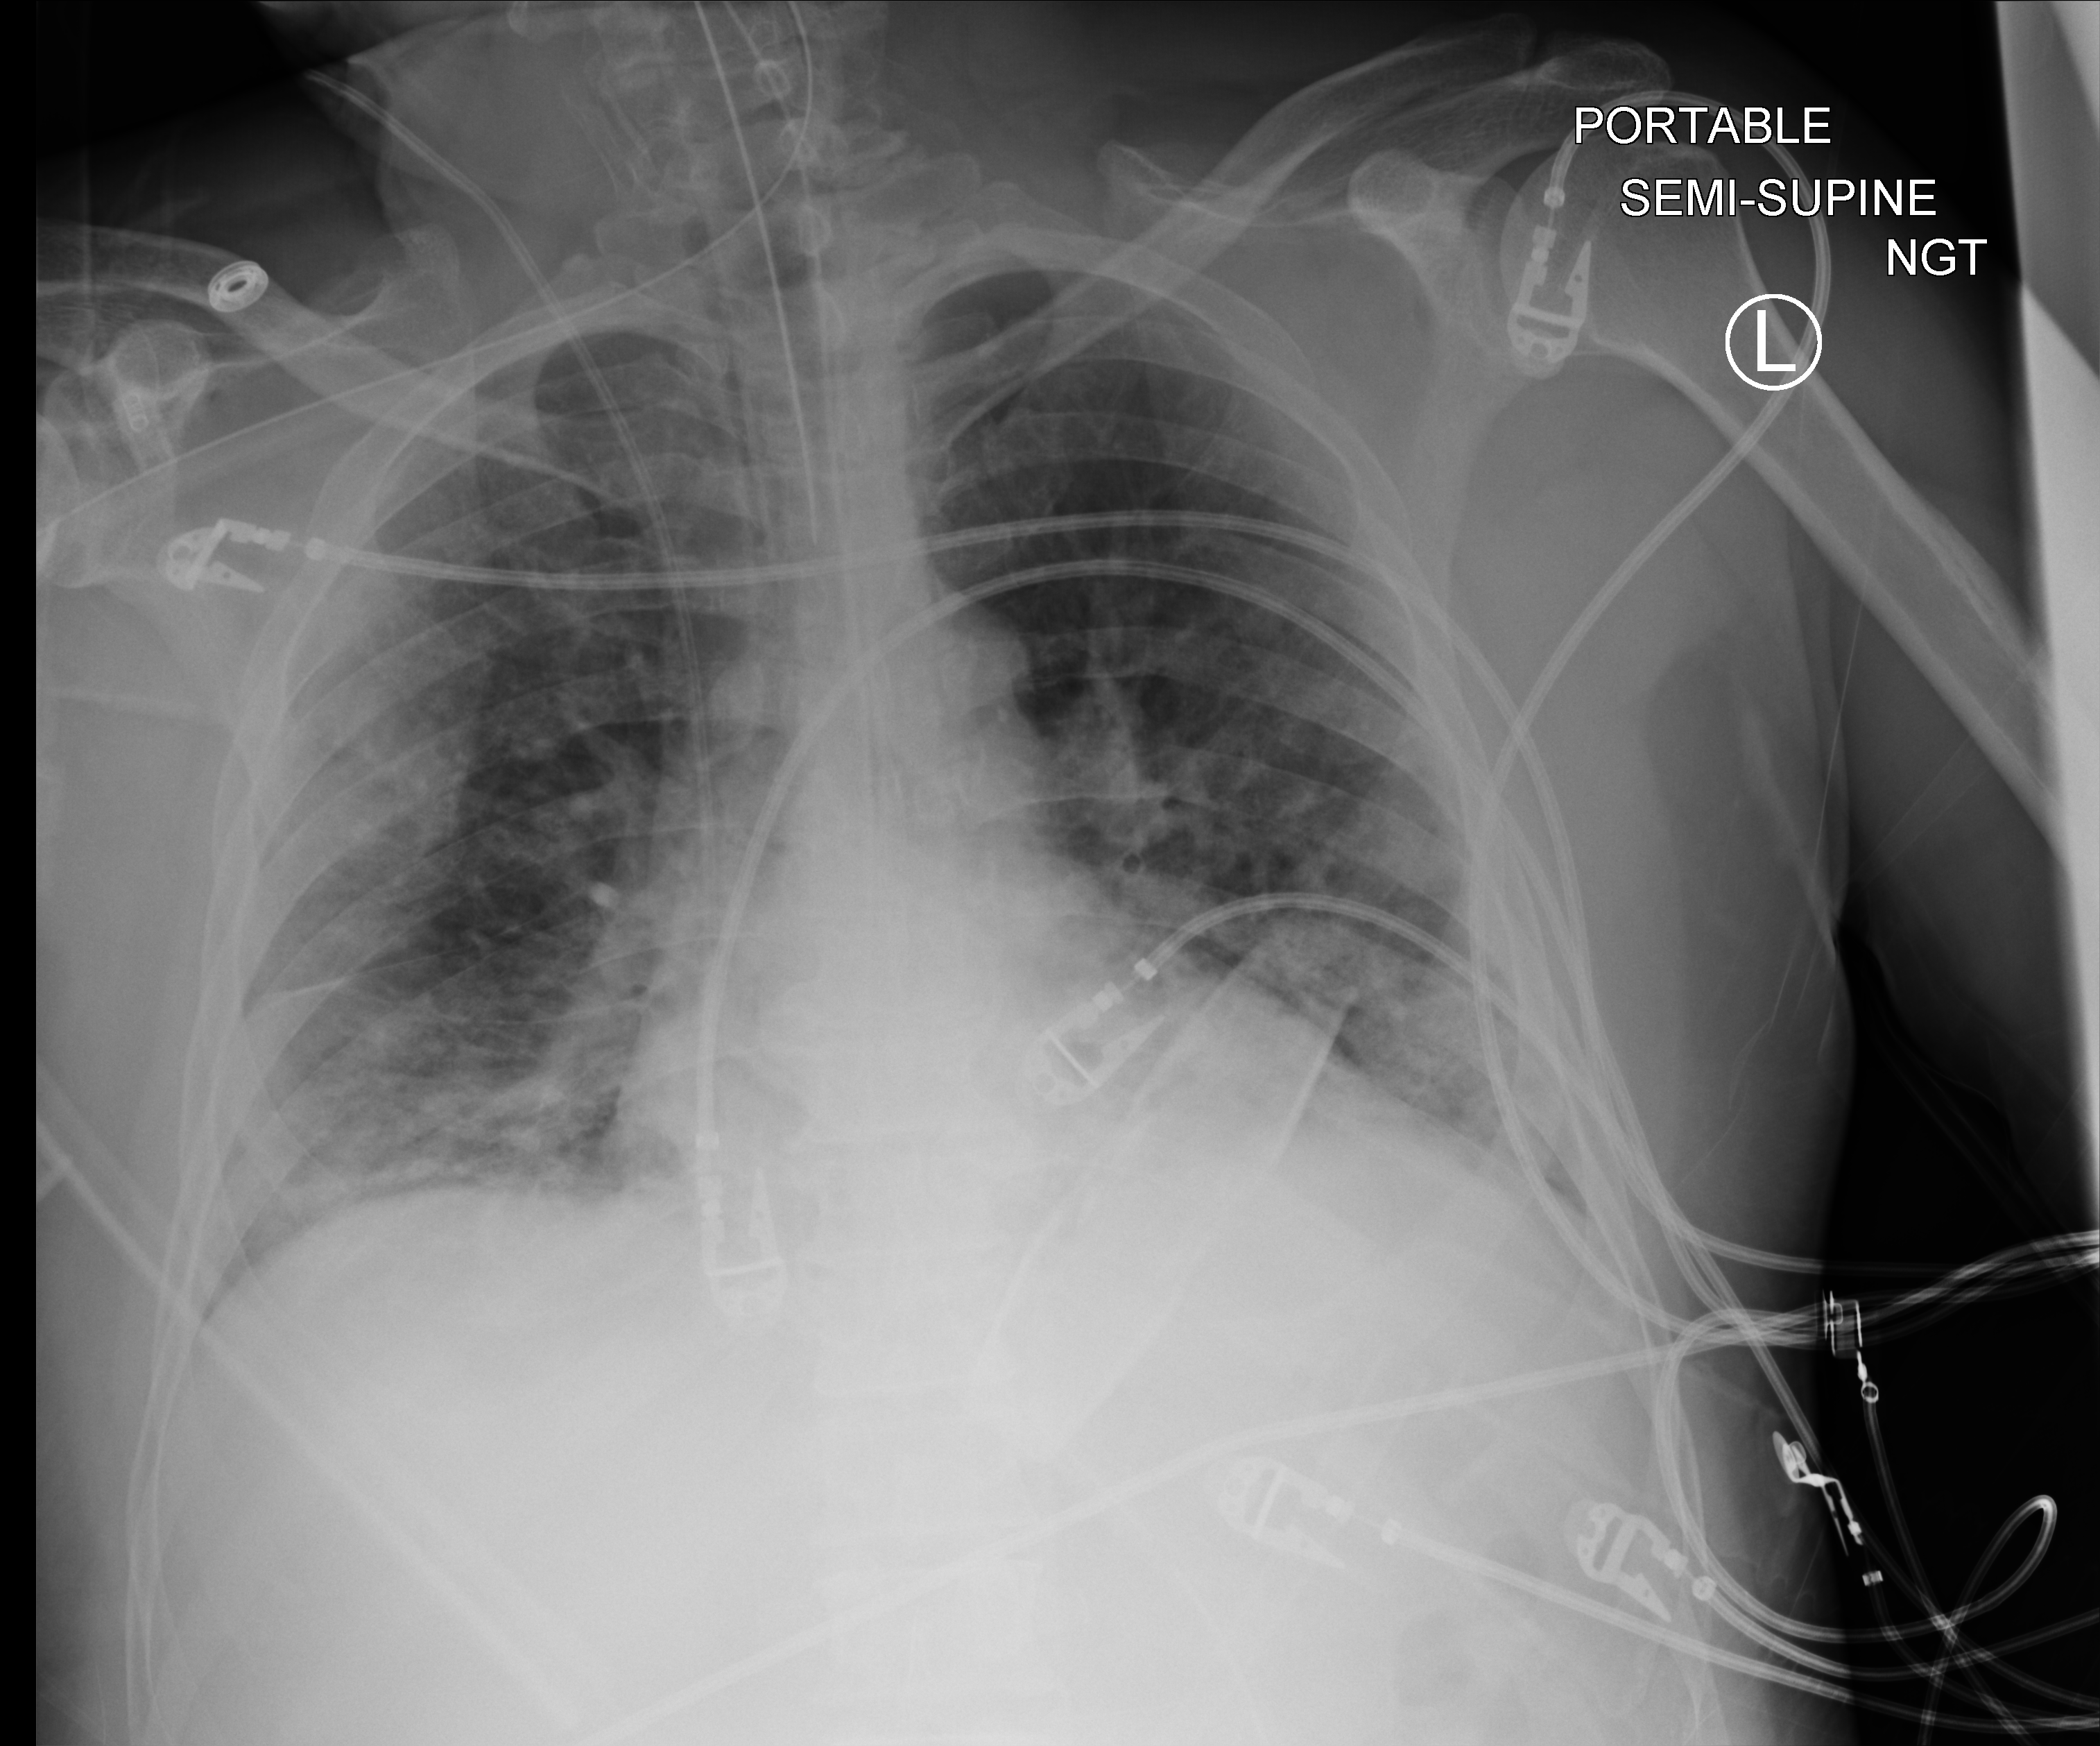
Frontal chest film.
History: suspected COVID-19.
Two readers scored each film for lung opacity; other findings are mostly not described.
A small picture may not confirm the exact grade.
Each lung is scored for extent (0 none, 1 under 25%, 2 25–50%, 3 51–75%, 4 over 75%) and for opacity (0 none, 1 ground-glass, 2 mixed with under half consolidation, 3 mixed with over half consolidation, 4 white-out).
Reader 1: extent right 2, left 2 (total 4); opacity right 1, left 1 (total 2).
Reader 2: extent right 3, left 2 (total 5); opacity right 2, left 2 (total 4).